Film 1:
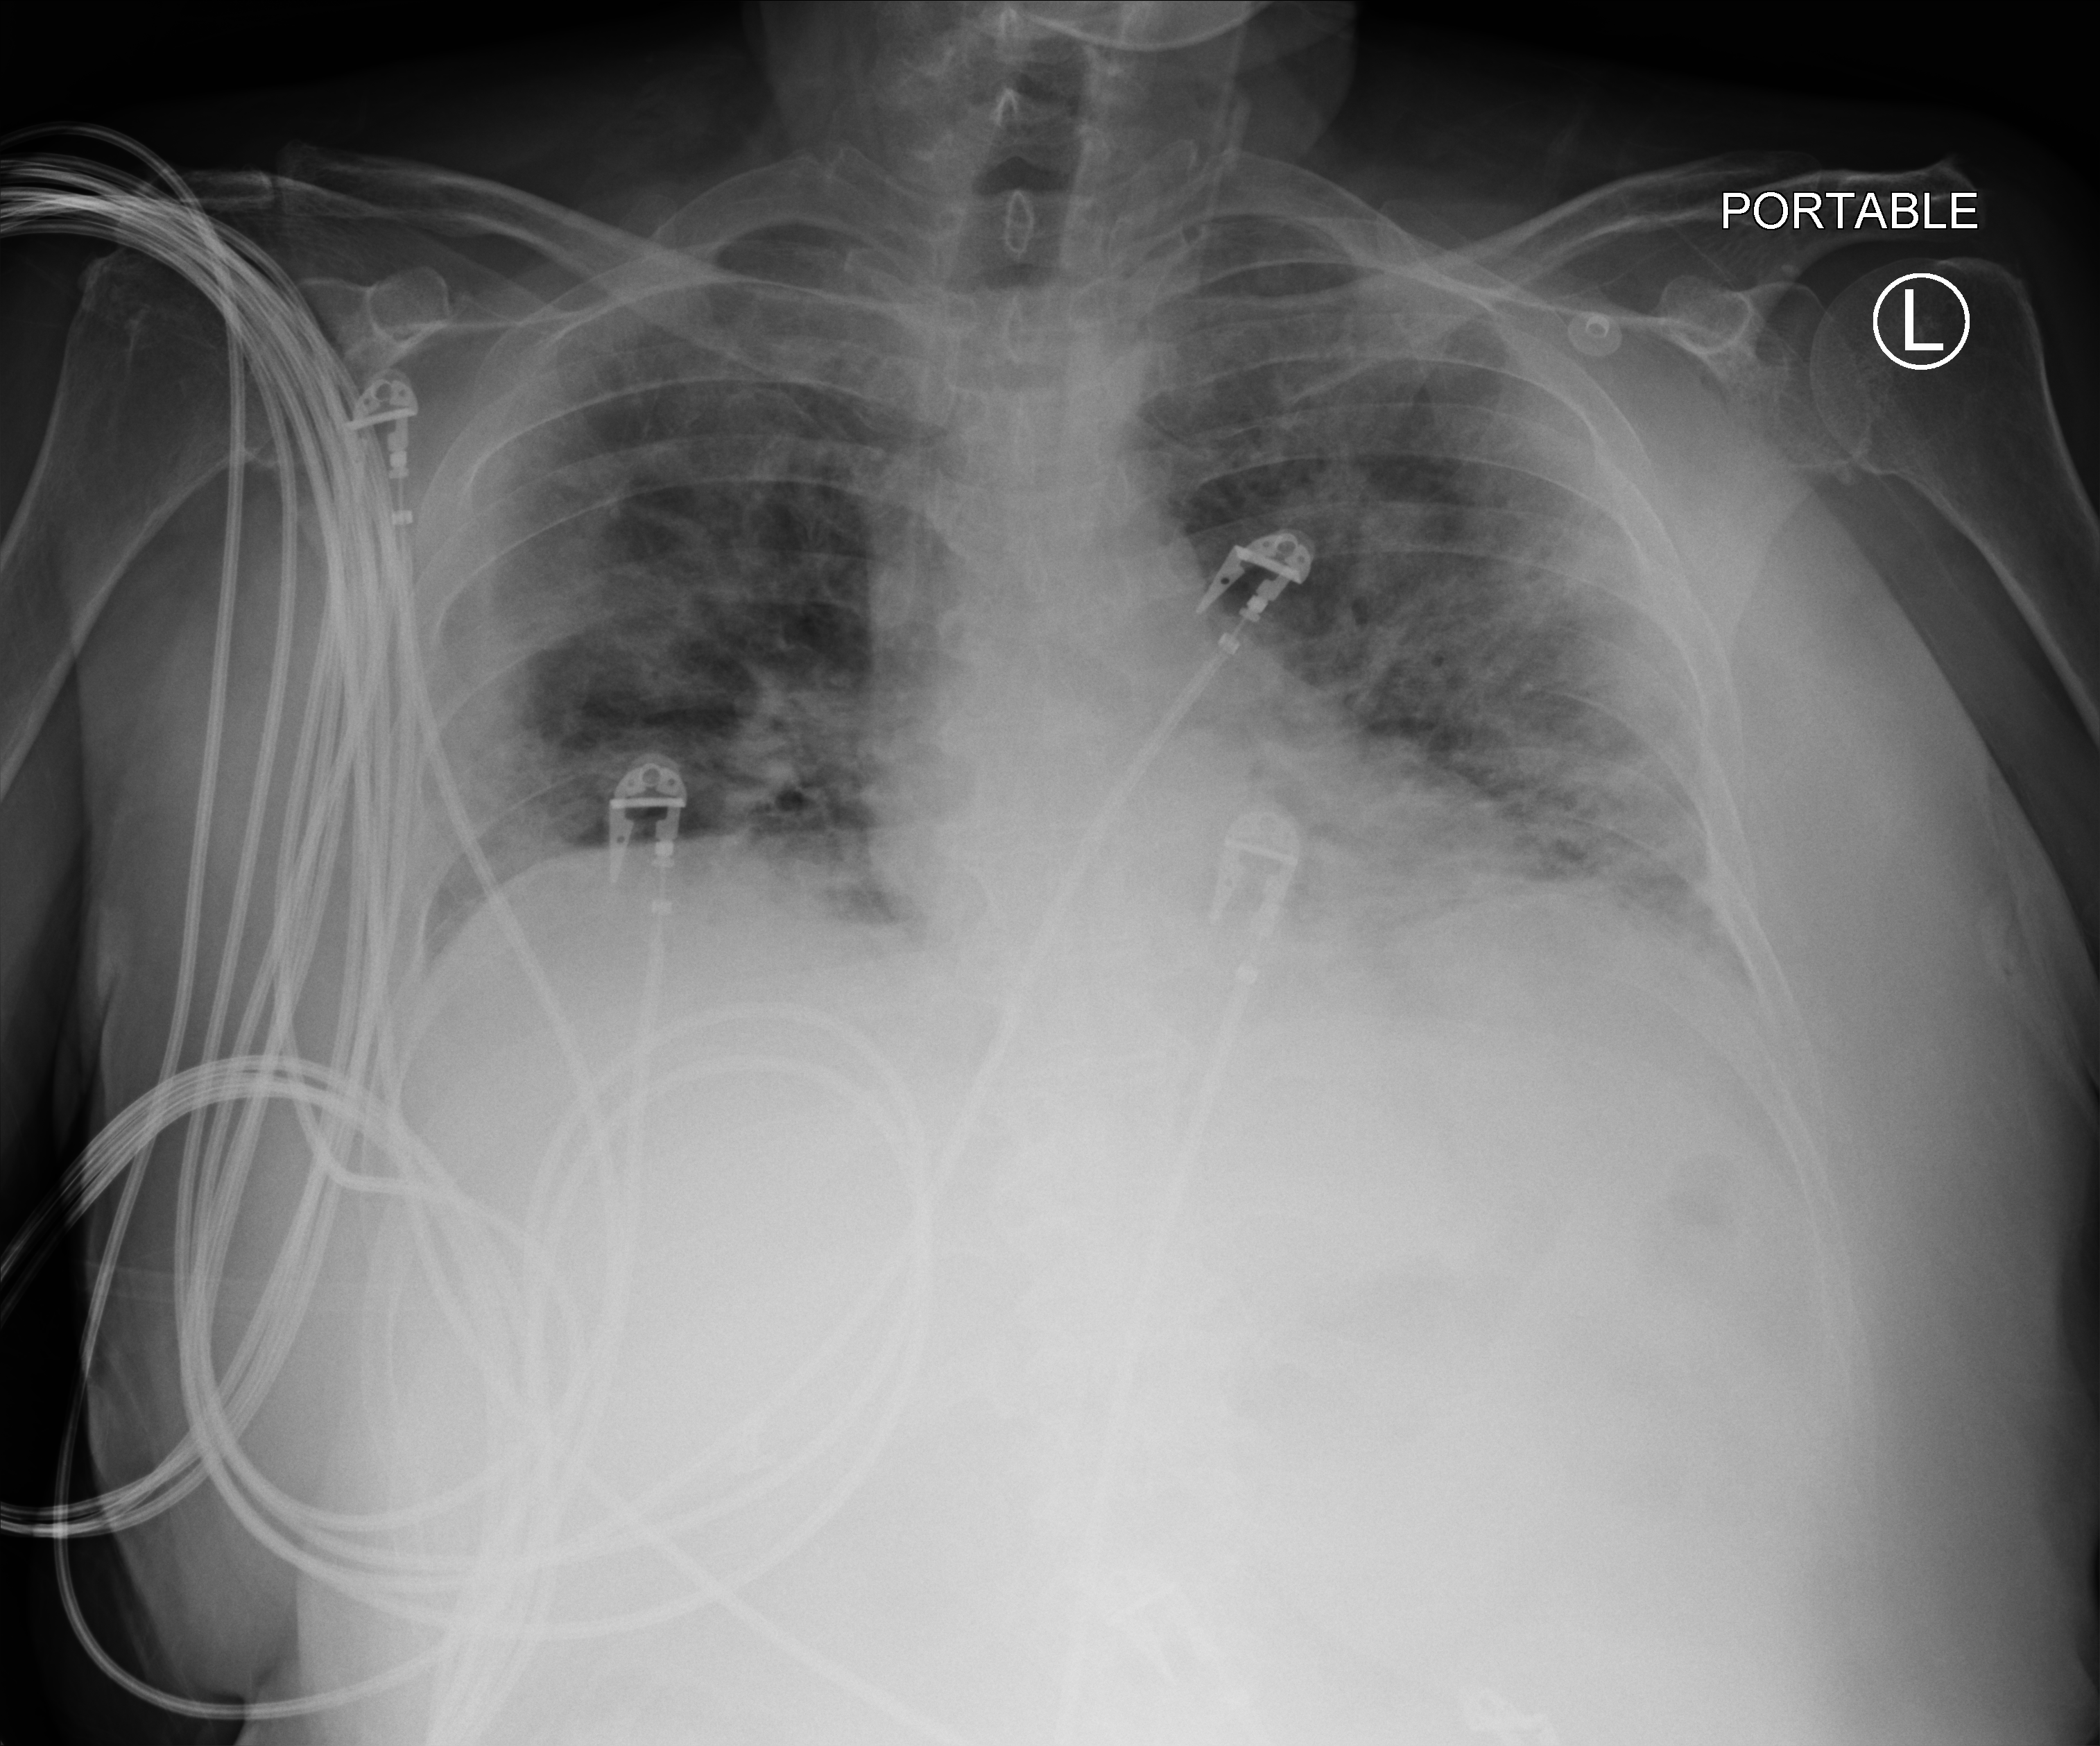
Frontal chest film.
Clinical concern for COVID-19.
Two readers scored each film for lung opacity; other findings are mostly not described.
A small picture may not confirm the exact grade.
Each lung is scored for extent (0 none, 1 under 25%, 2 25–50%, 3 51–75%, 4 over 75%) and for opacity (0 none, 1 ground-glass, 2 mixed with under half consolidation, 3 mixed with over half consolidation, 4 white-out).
Reader 1: extent right 3, left 3 (total 6); opacity right 3, left 2 (total 5).
Reader 2: extent right 2, left 3 (total 5); opacity right 2, left 2 (total 4).
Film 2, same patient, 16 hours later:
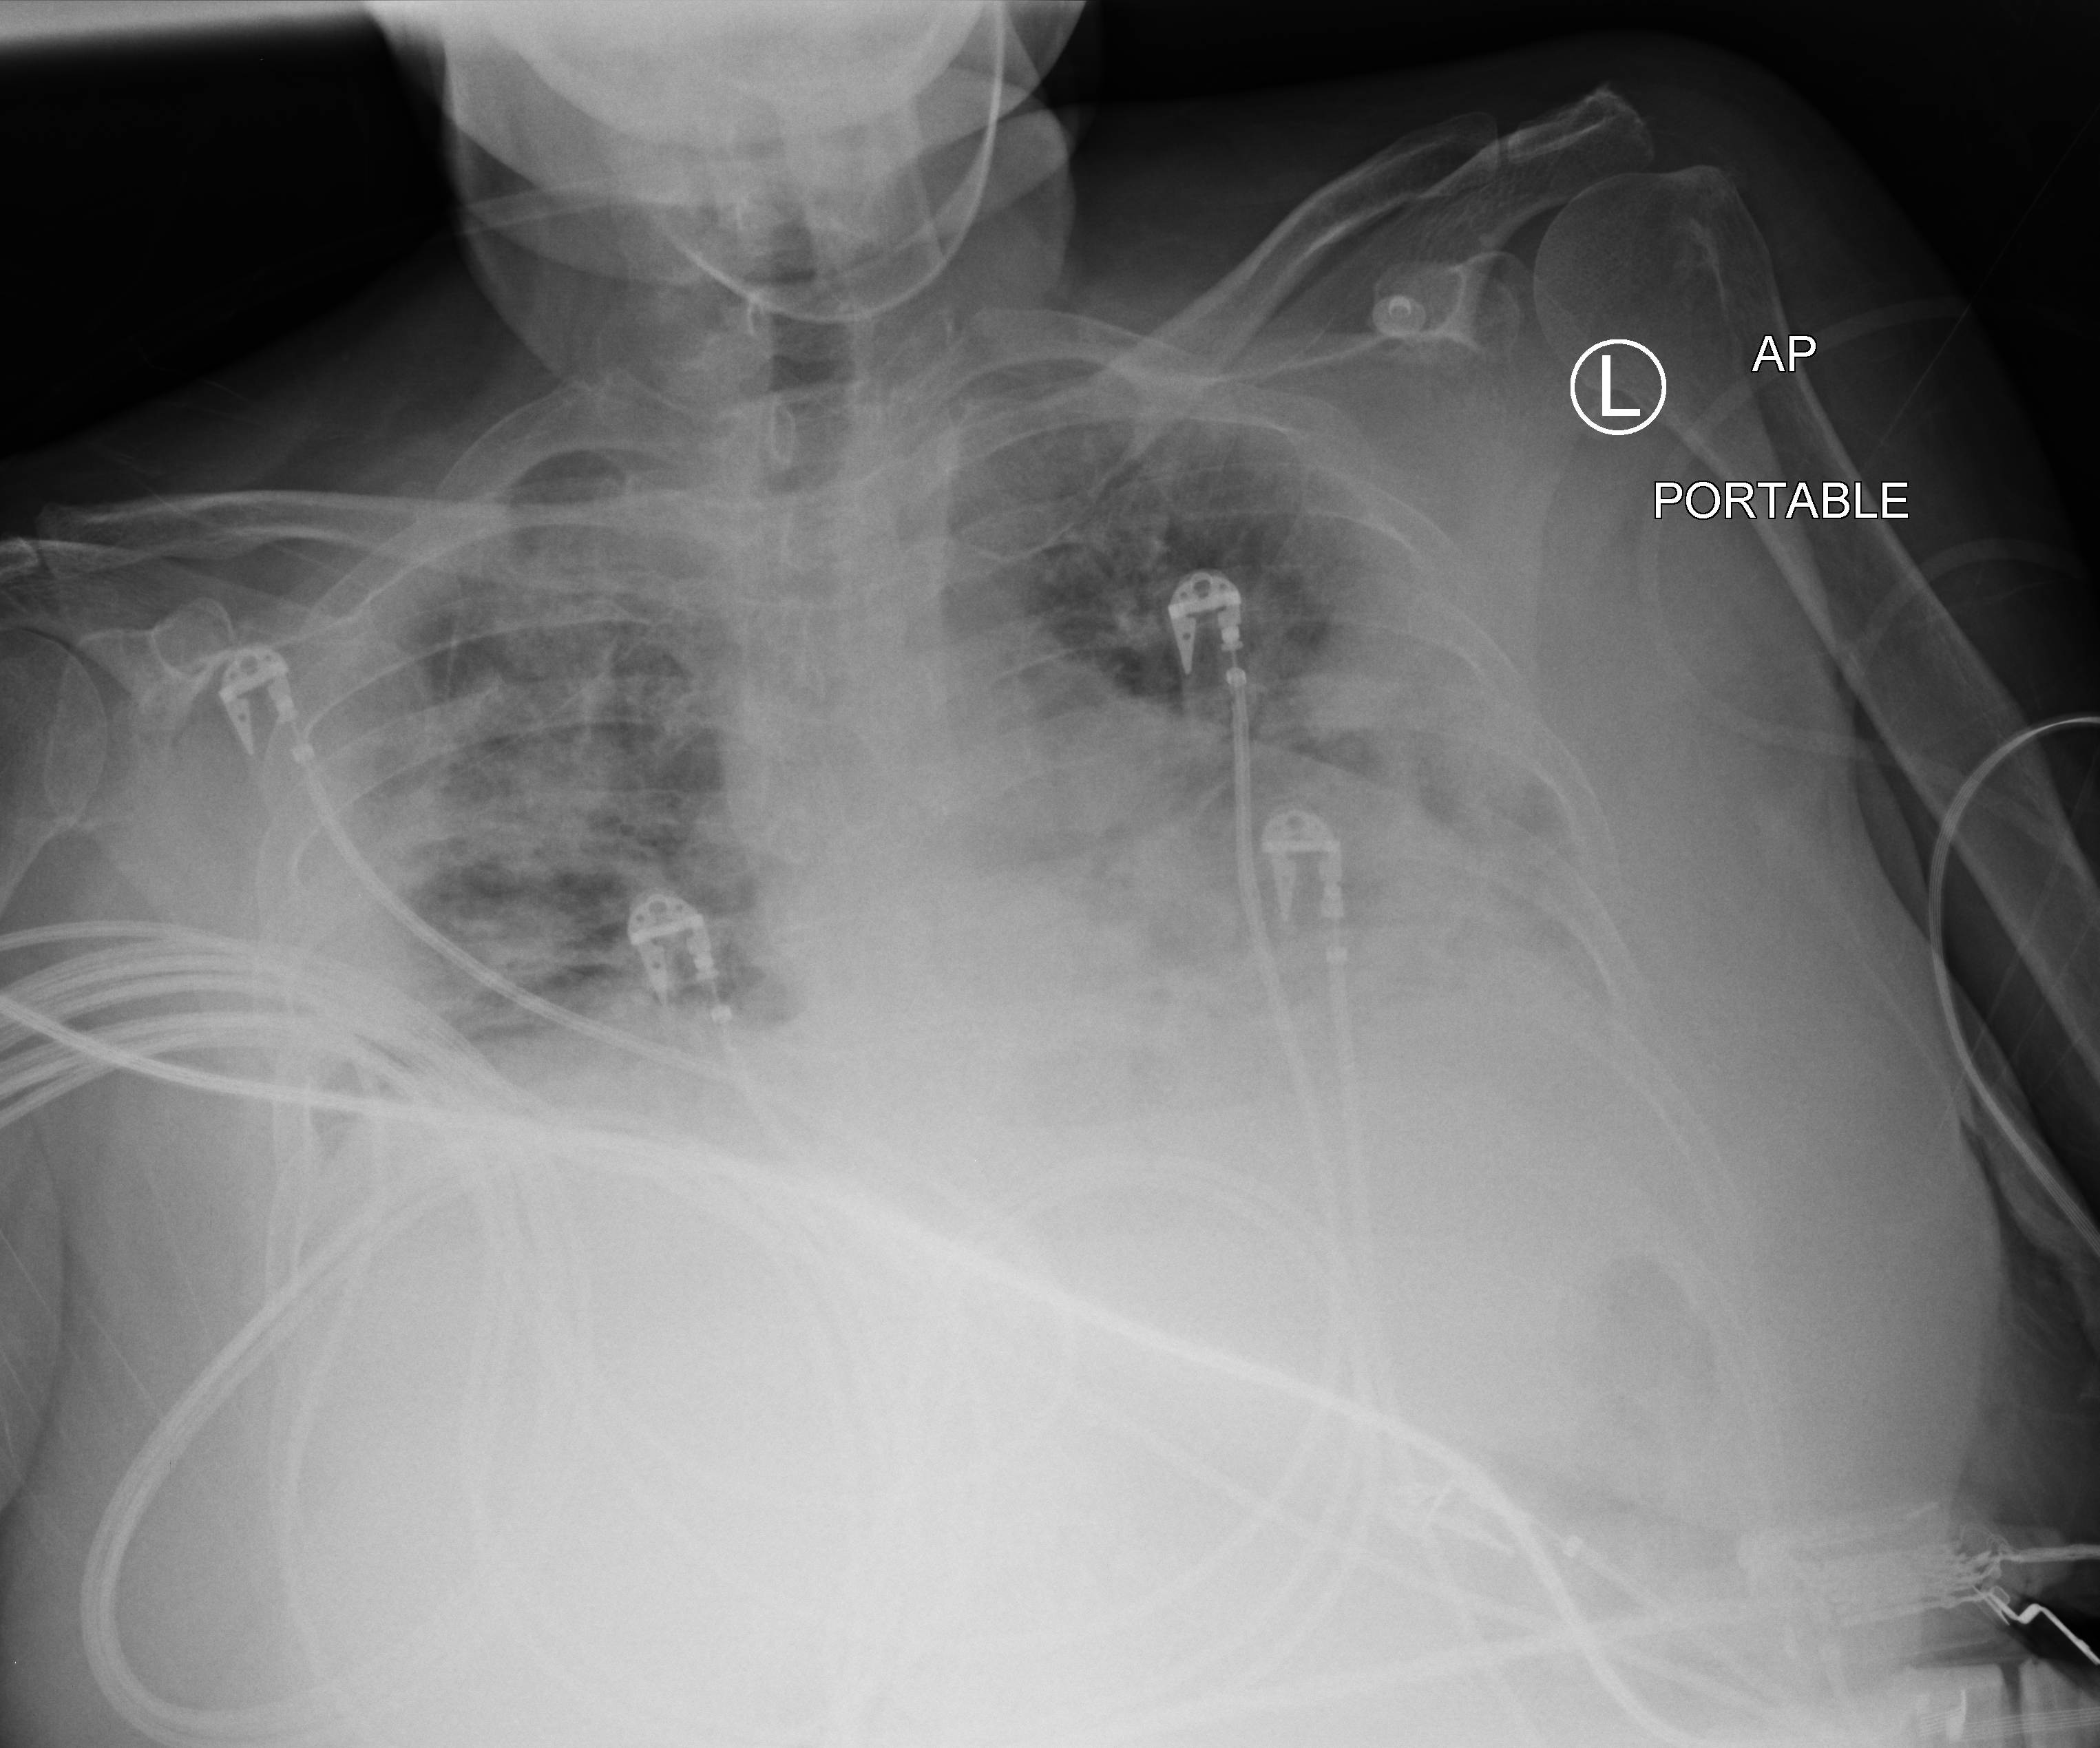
Reader 1: extent right 3, left 3 (total 6); opacity right 3, left 3 (total 6).
Reader 2: extent right 3, left 3 (total 6); opacity right 2, left 2 (total 4).
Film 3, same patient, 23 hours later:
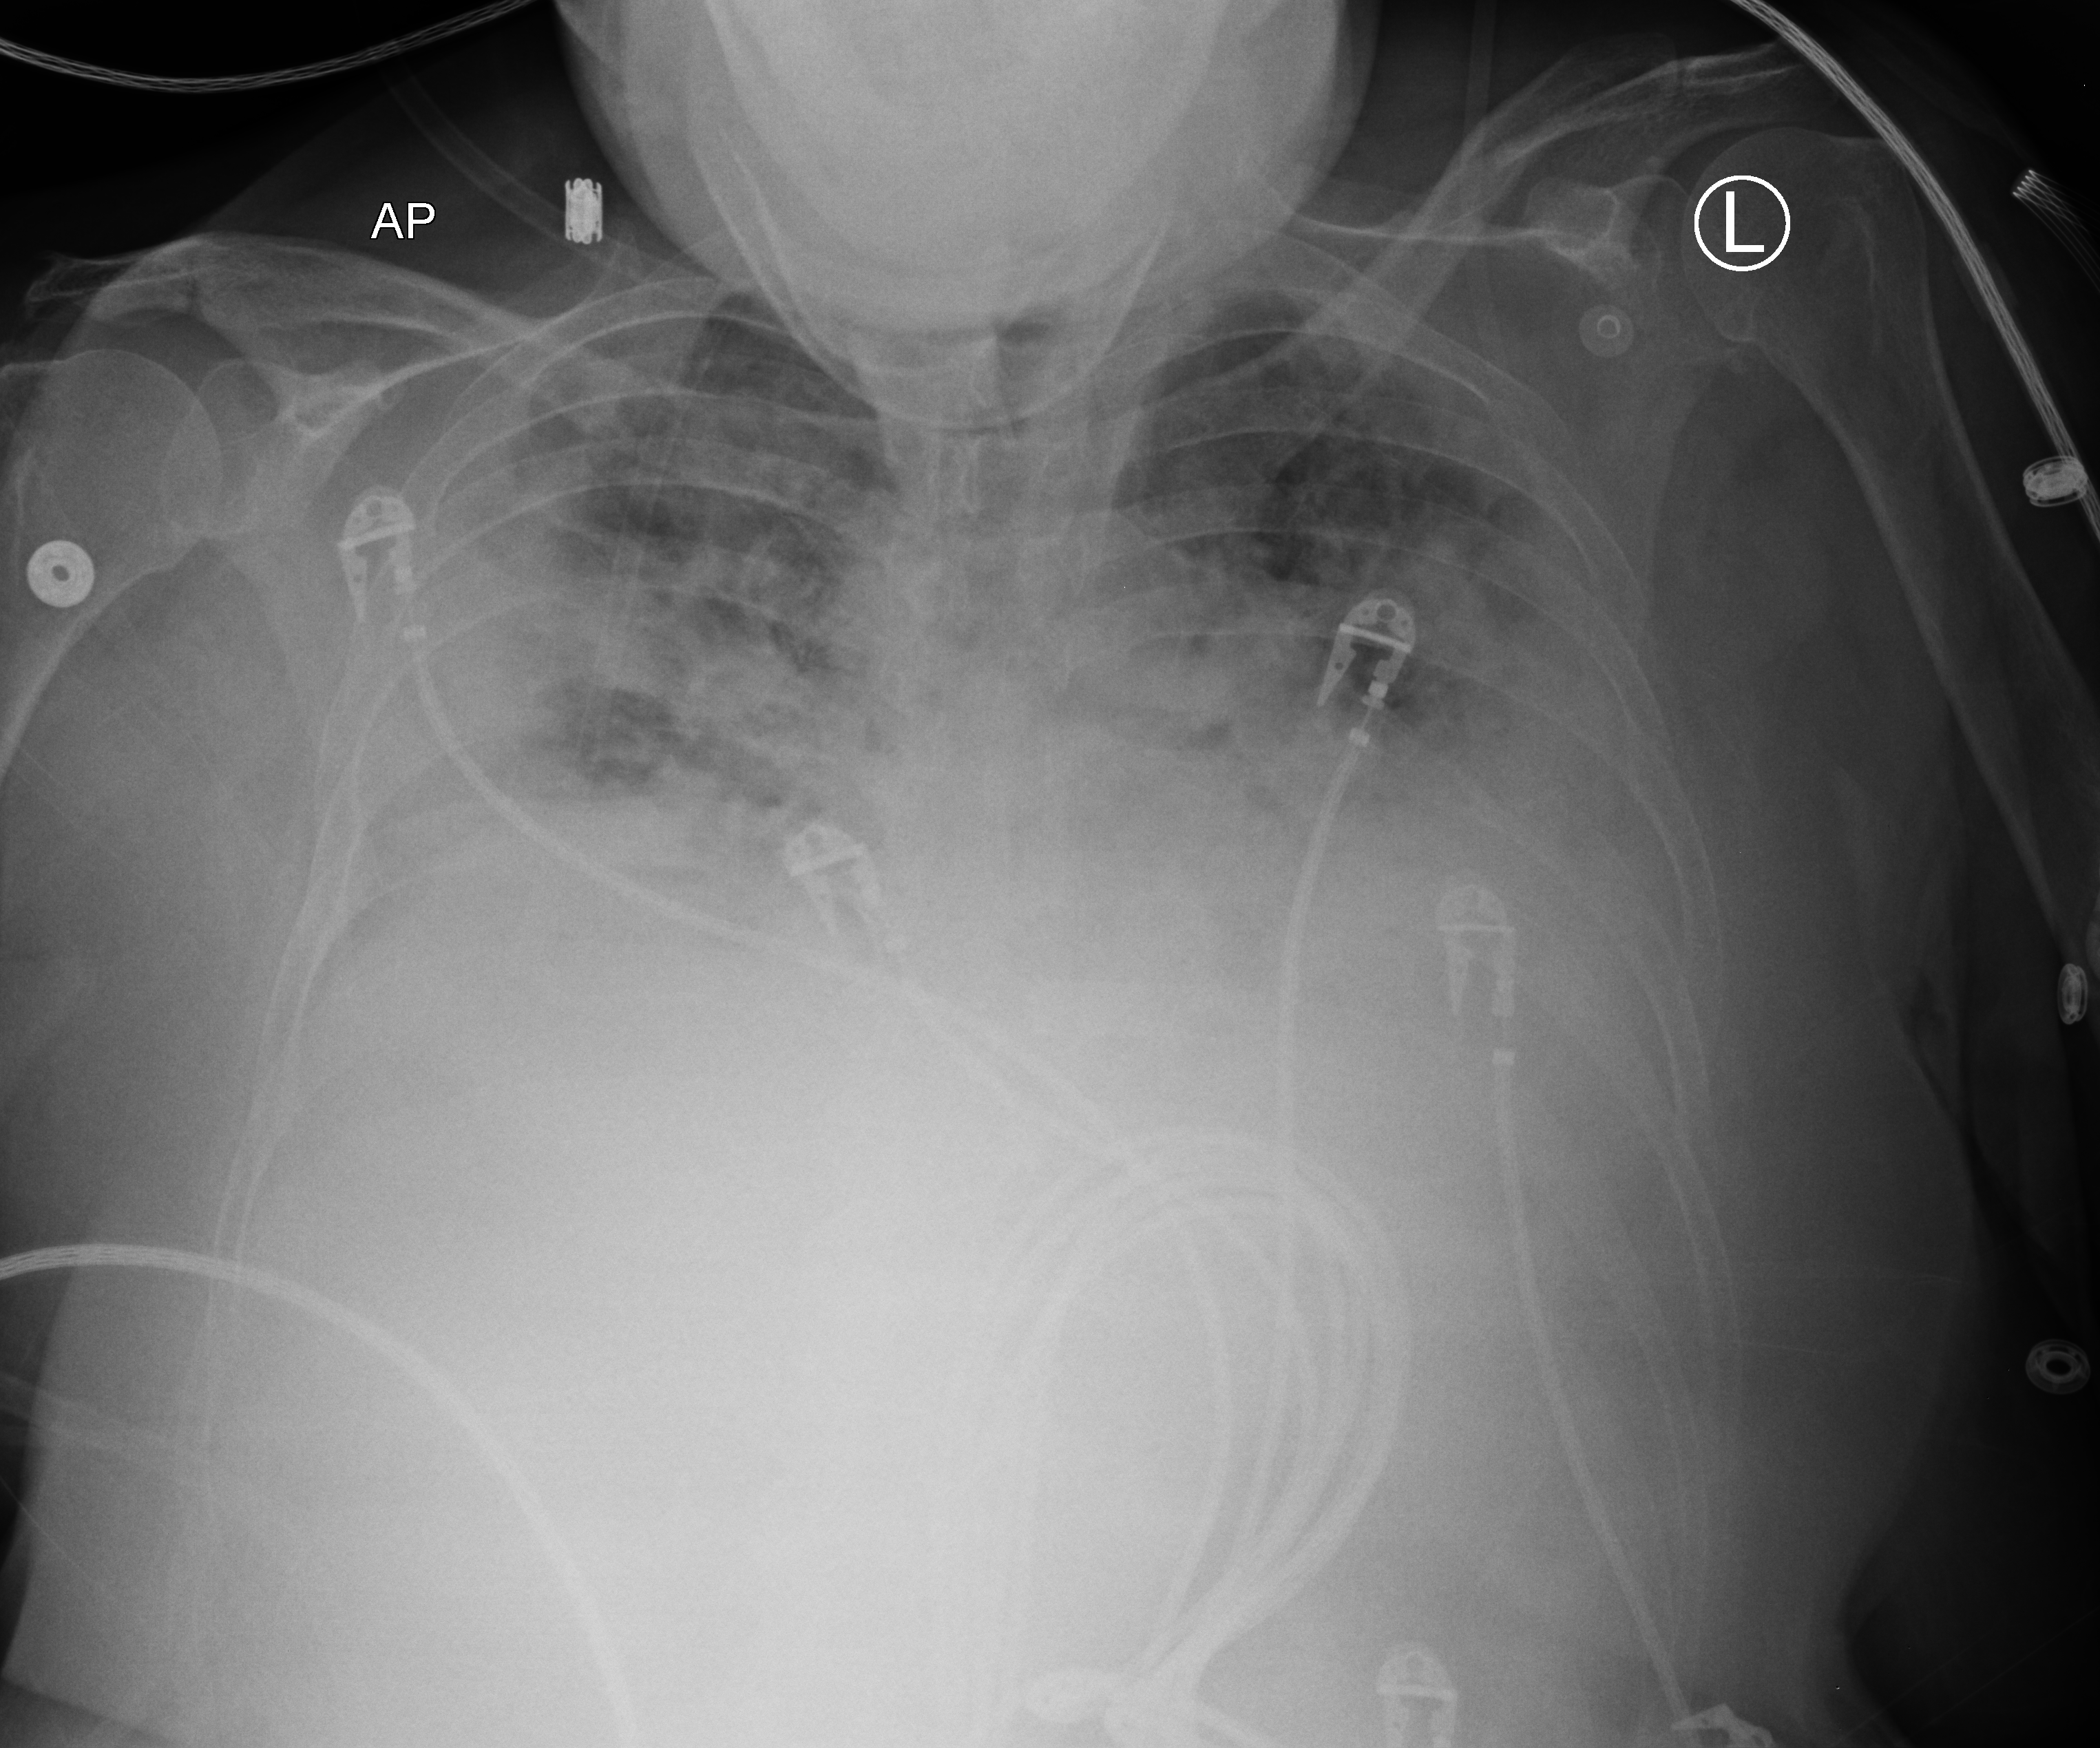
Reader 1: extent right 4, left 4 (total 8); opacity right 3, left 3 (total 6).
Reader 2: extent right 3, left 3 (total 6); opacity right 3, left 3 (total 6).
Mean total extent rose from 5.5 of 8 on the first film to 7 on the last.